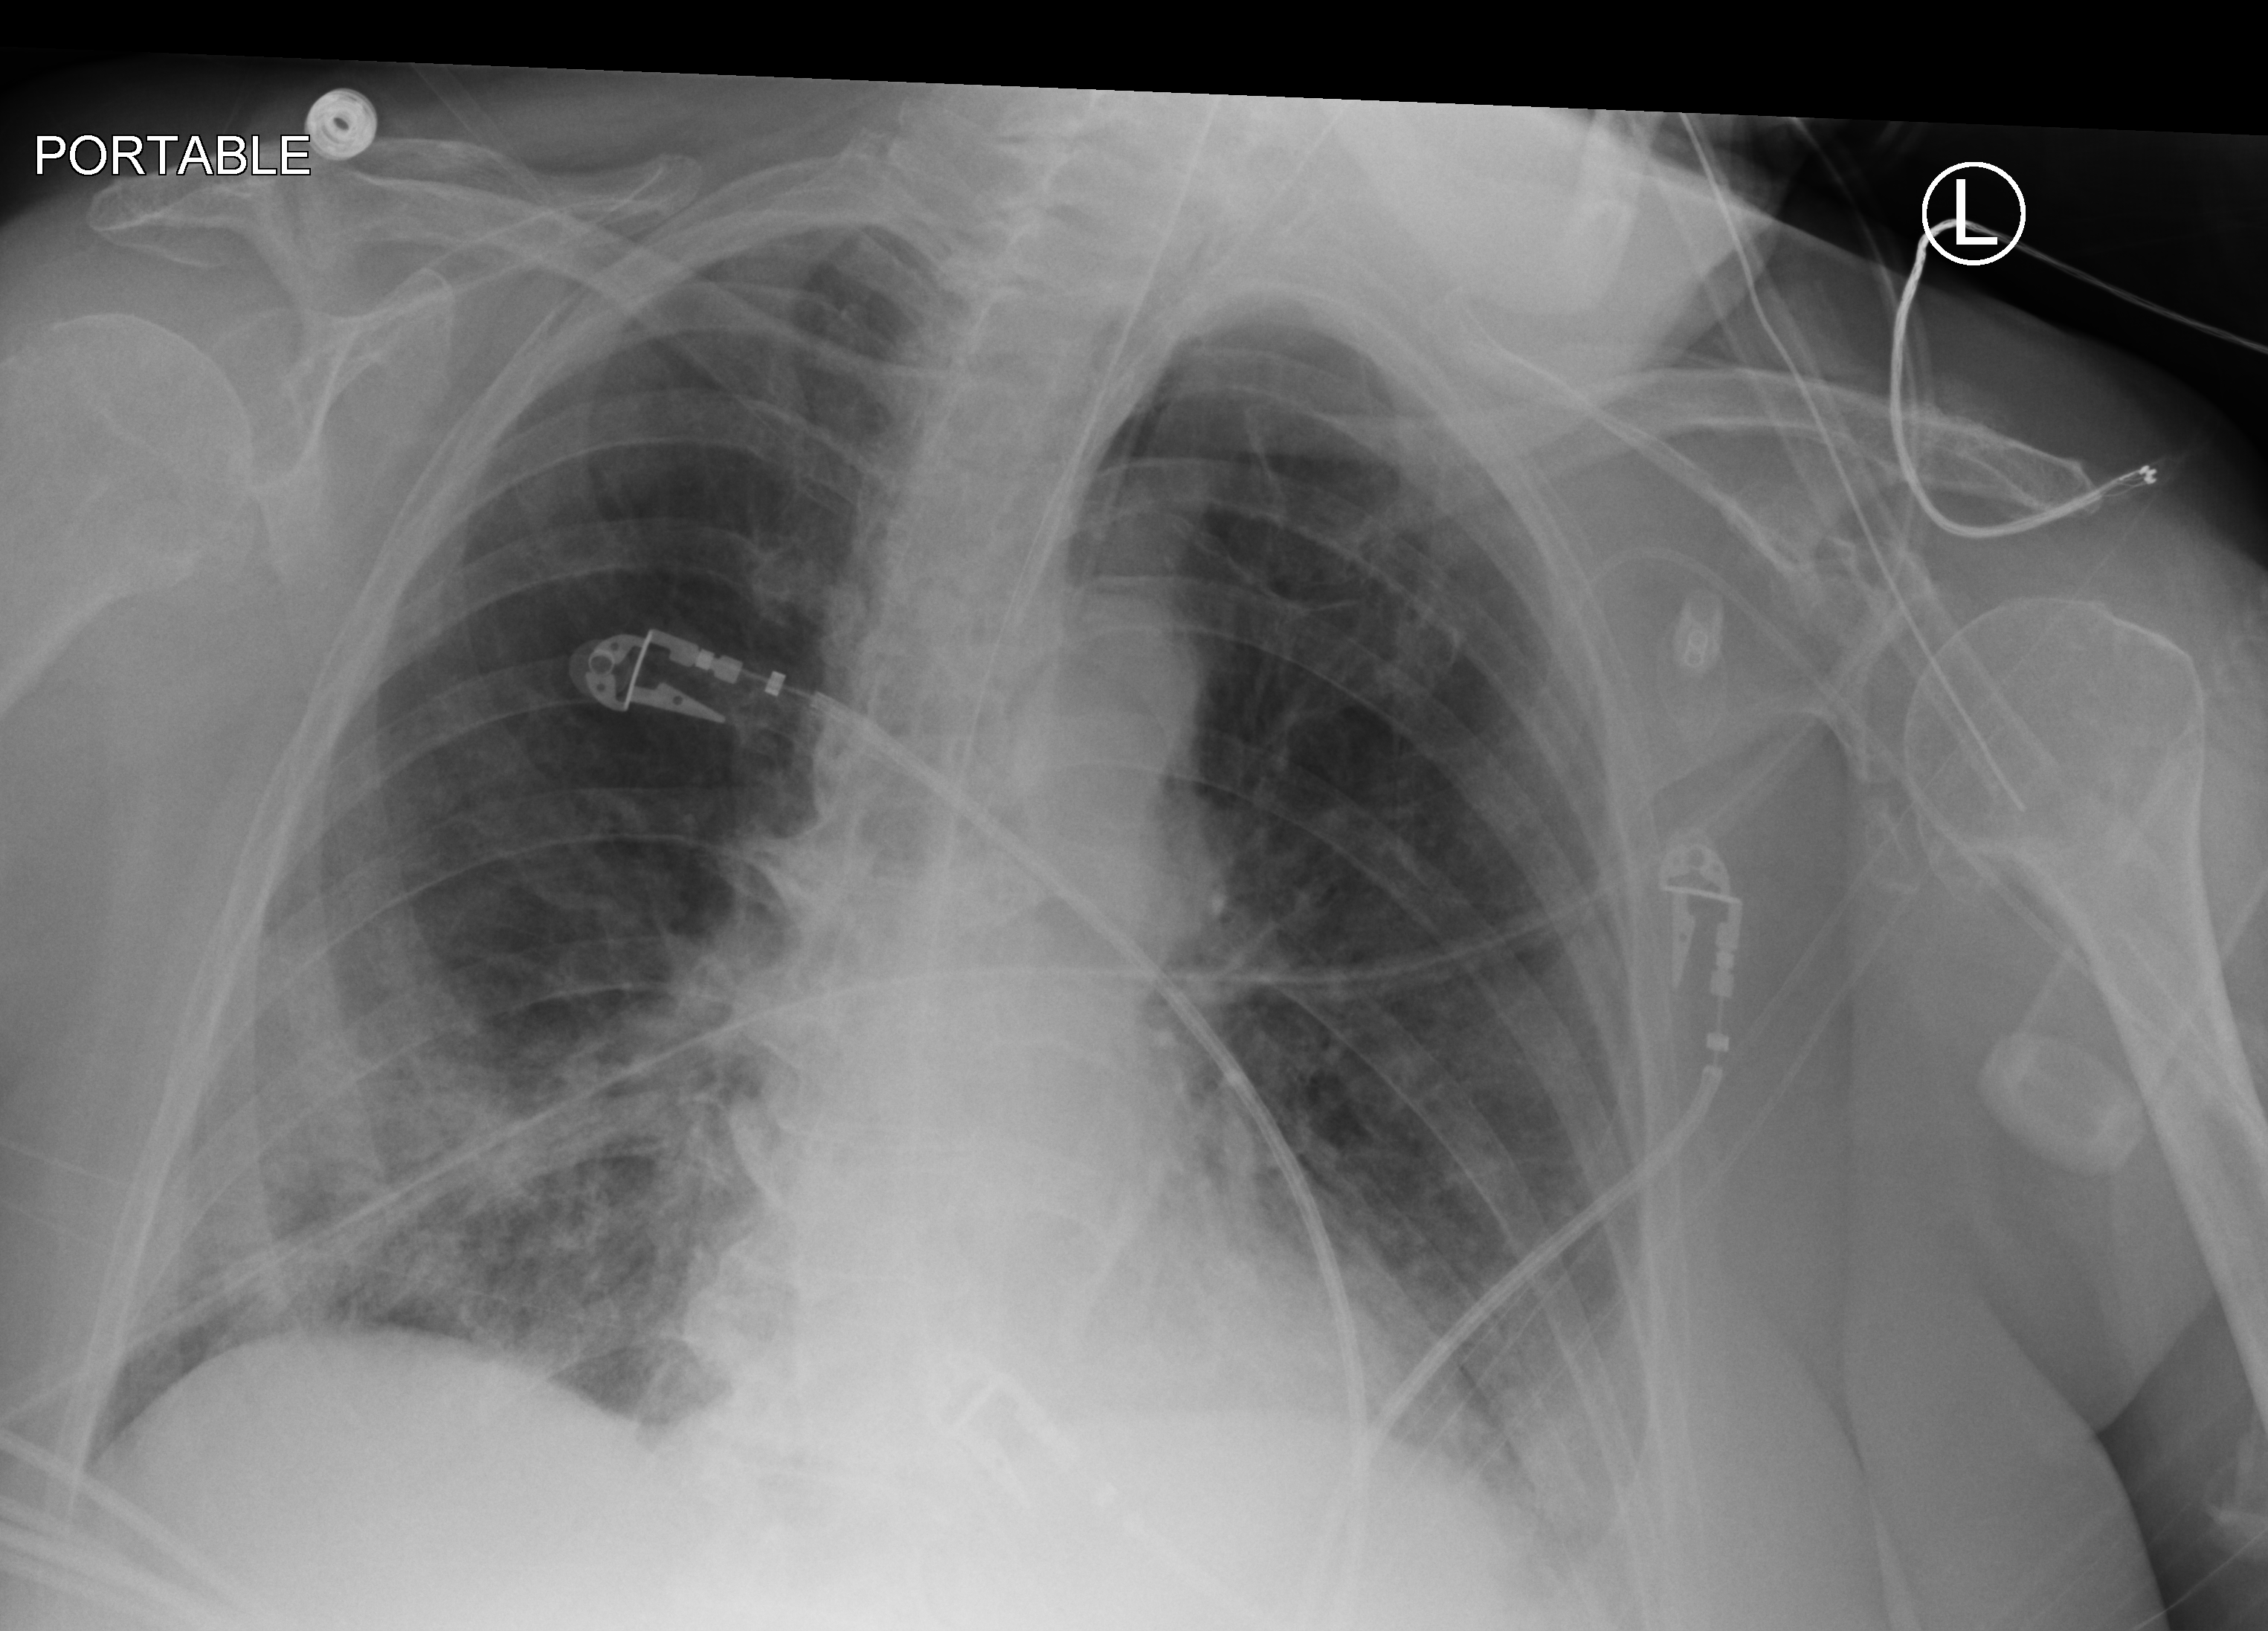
Frontal chest radiograph.
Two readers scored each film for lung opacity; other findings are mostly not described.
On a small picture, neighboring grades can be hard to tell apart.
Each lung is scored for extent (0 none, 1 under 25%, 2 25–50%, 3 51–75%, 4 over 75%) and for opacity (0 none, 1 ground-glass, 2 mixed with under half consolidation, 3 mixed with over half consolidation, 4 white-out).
Reader 1: extent right 1, left 1 (total 2); opacity right 2, left 1 (total 3).
Reader 2: extent right 1, left 1 (total 2); opacity right 1, left 1 (total 2).